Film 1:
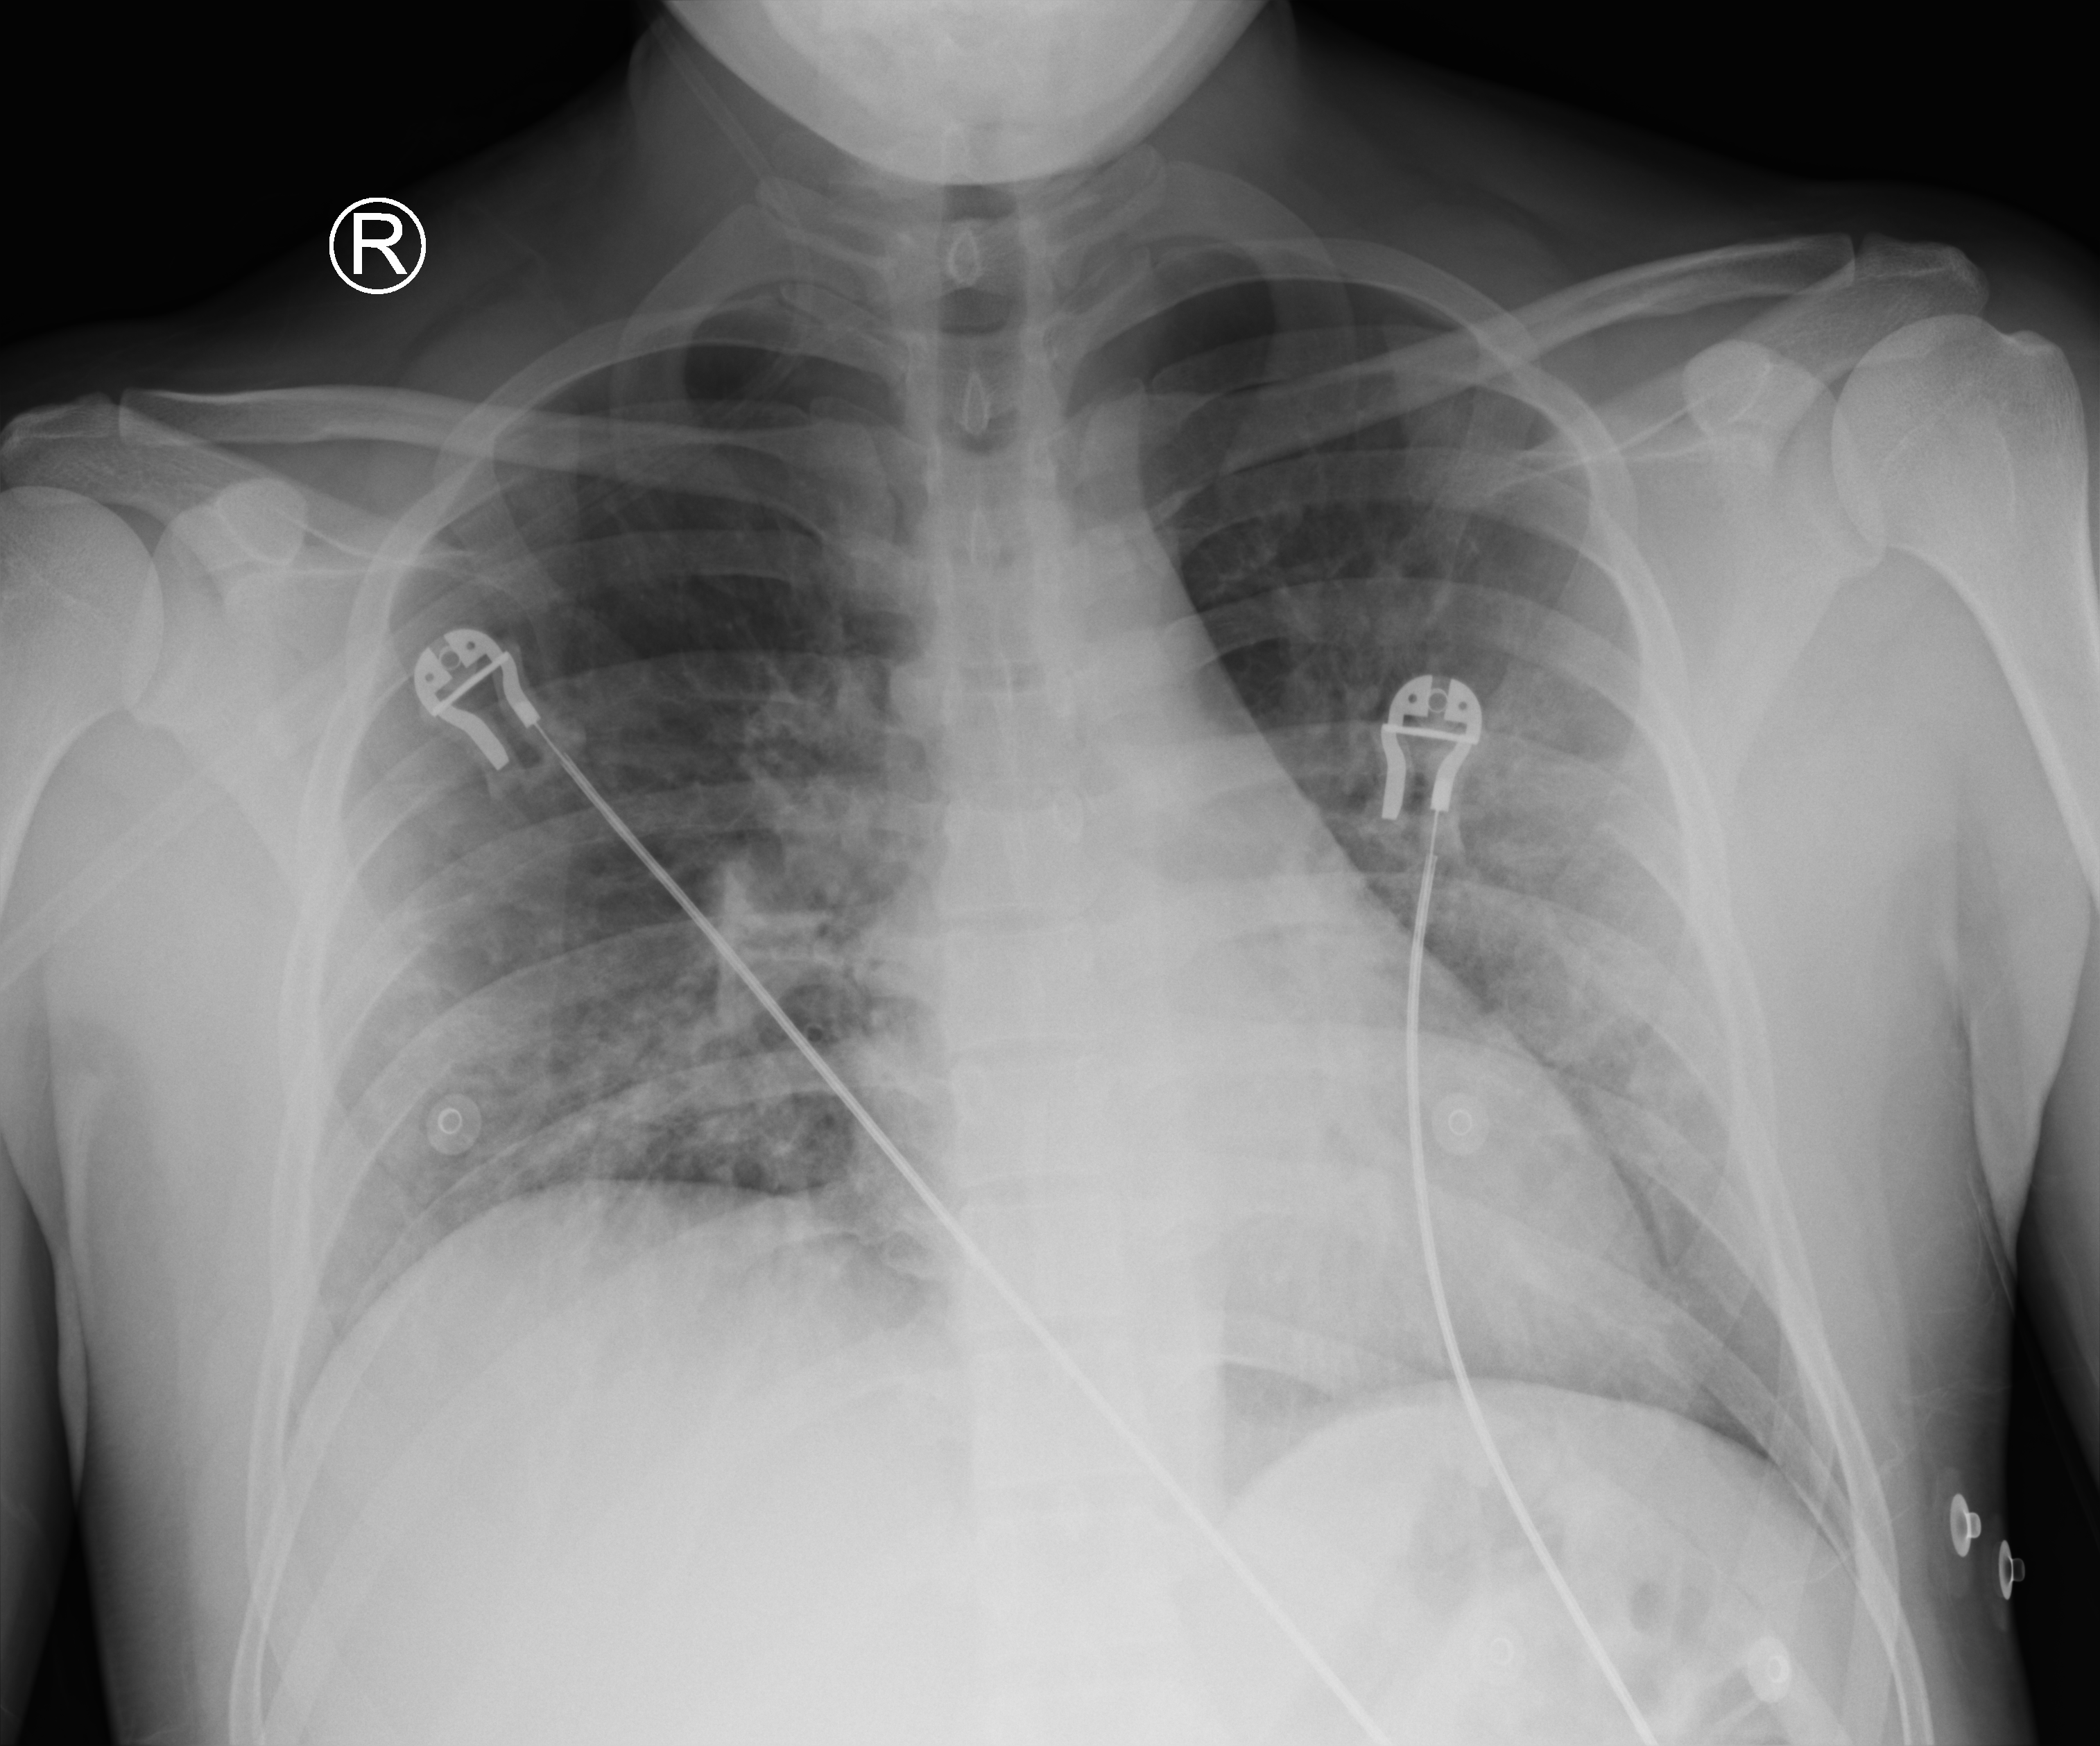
Frontal chest radiograph.
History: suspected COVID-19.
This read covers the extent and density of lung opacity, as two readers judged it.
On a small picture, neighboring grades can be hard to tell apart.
Right lung: one reader saw ground-glass opacity, involving 25–50%; the other saw mixed opacity, mostly ground-glass, involving 25–50%. Left lung: one reader saw ground-glass opacity, involving 51–75%; the other saw mixed opacity, mostly ground-glass, involving 51–75%.
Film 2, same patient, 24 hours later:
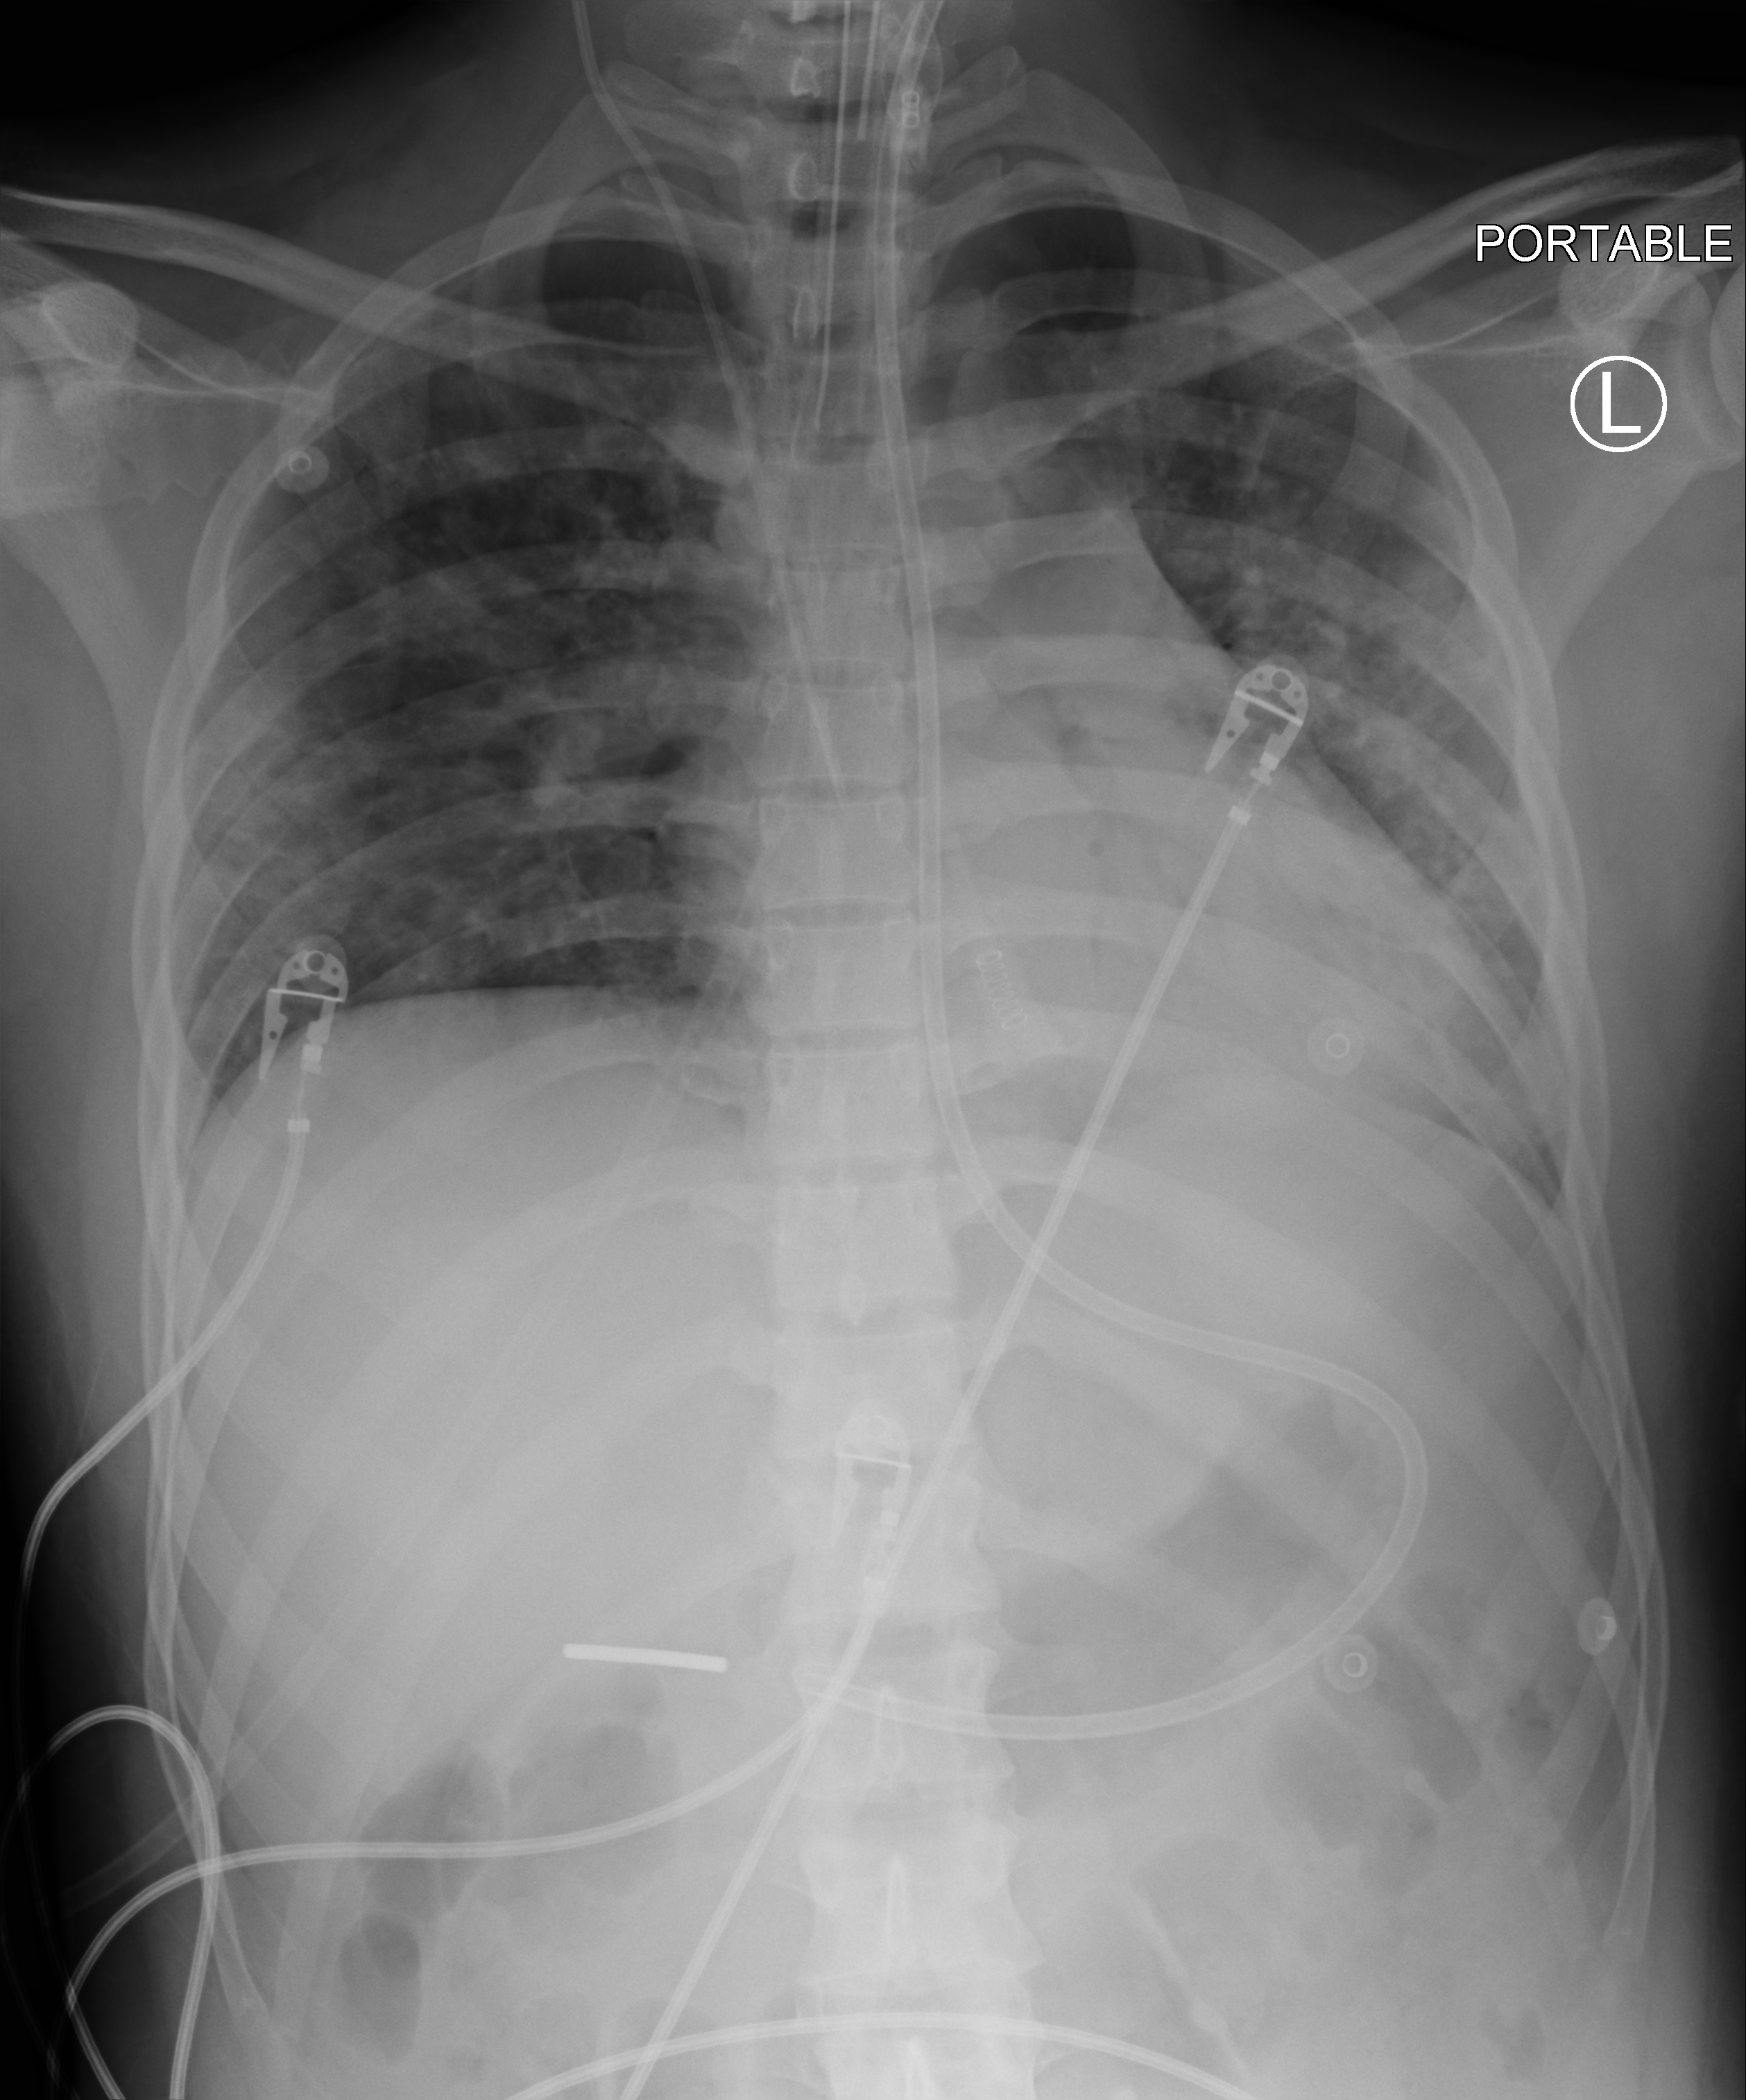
Right lung: mixed opacity, mostly ground-glass, involving 25–75% (readers differ). Left lung: mixed opacity, mostly ground-glass, involving 51–75%.
From the first film to the last, mean total extent rose from 5 to 5.5 of 8.